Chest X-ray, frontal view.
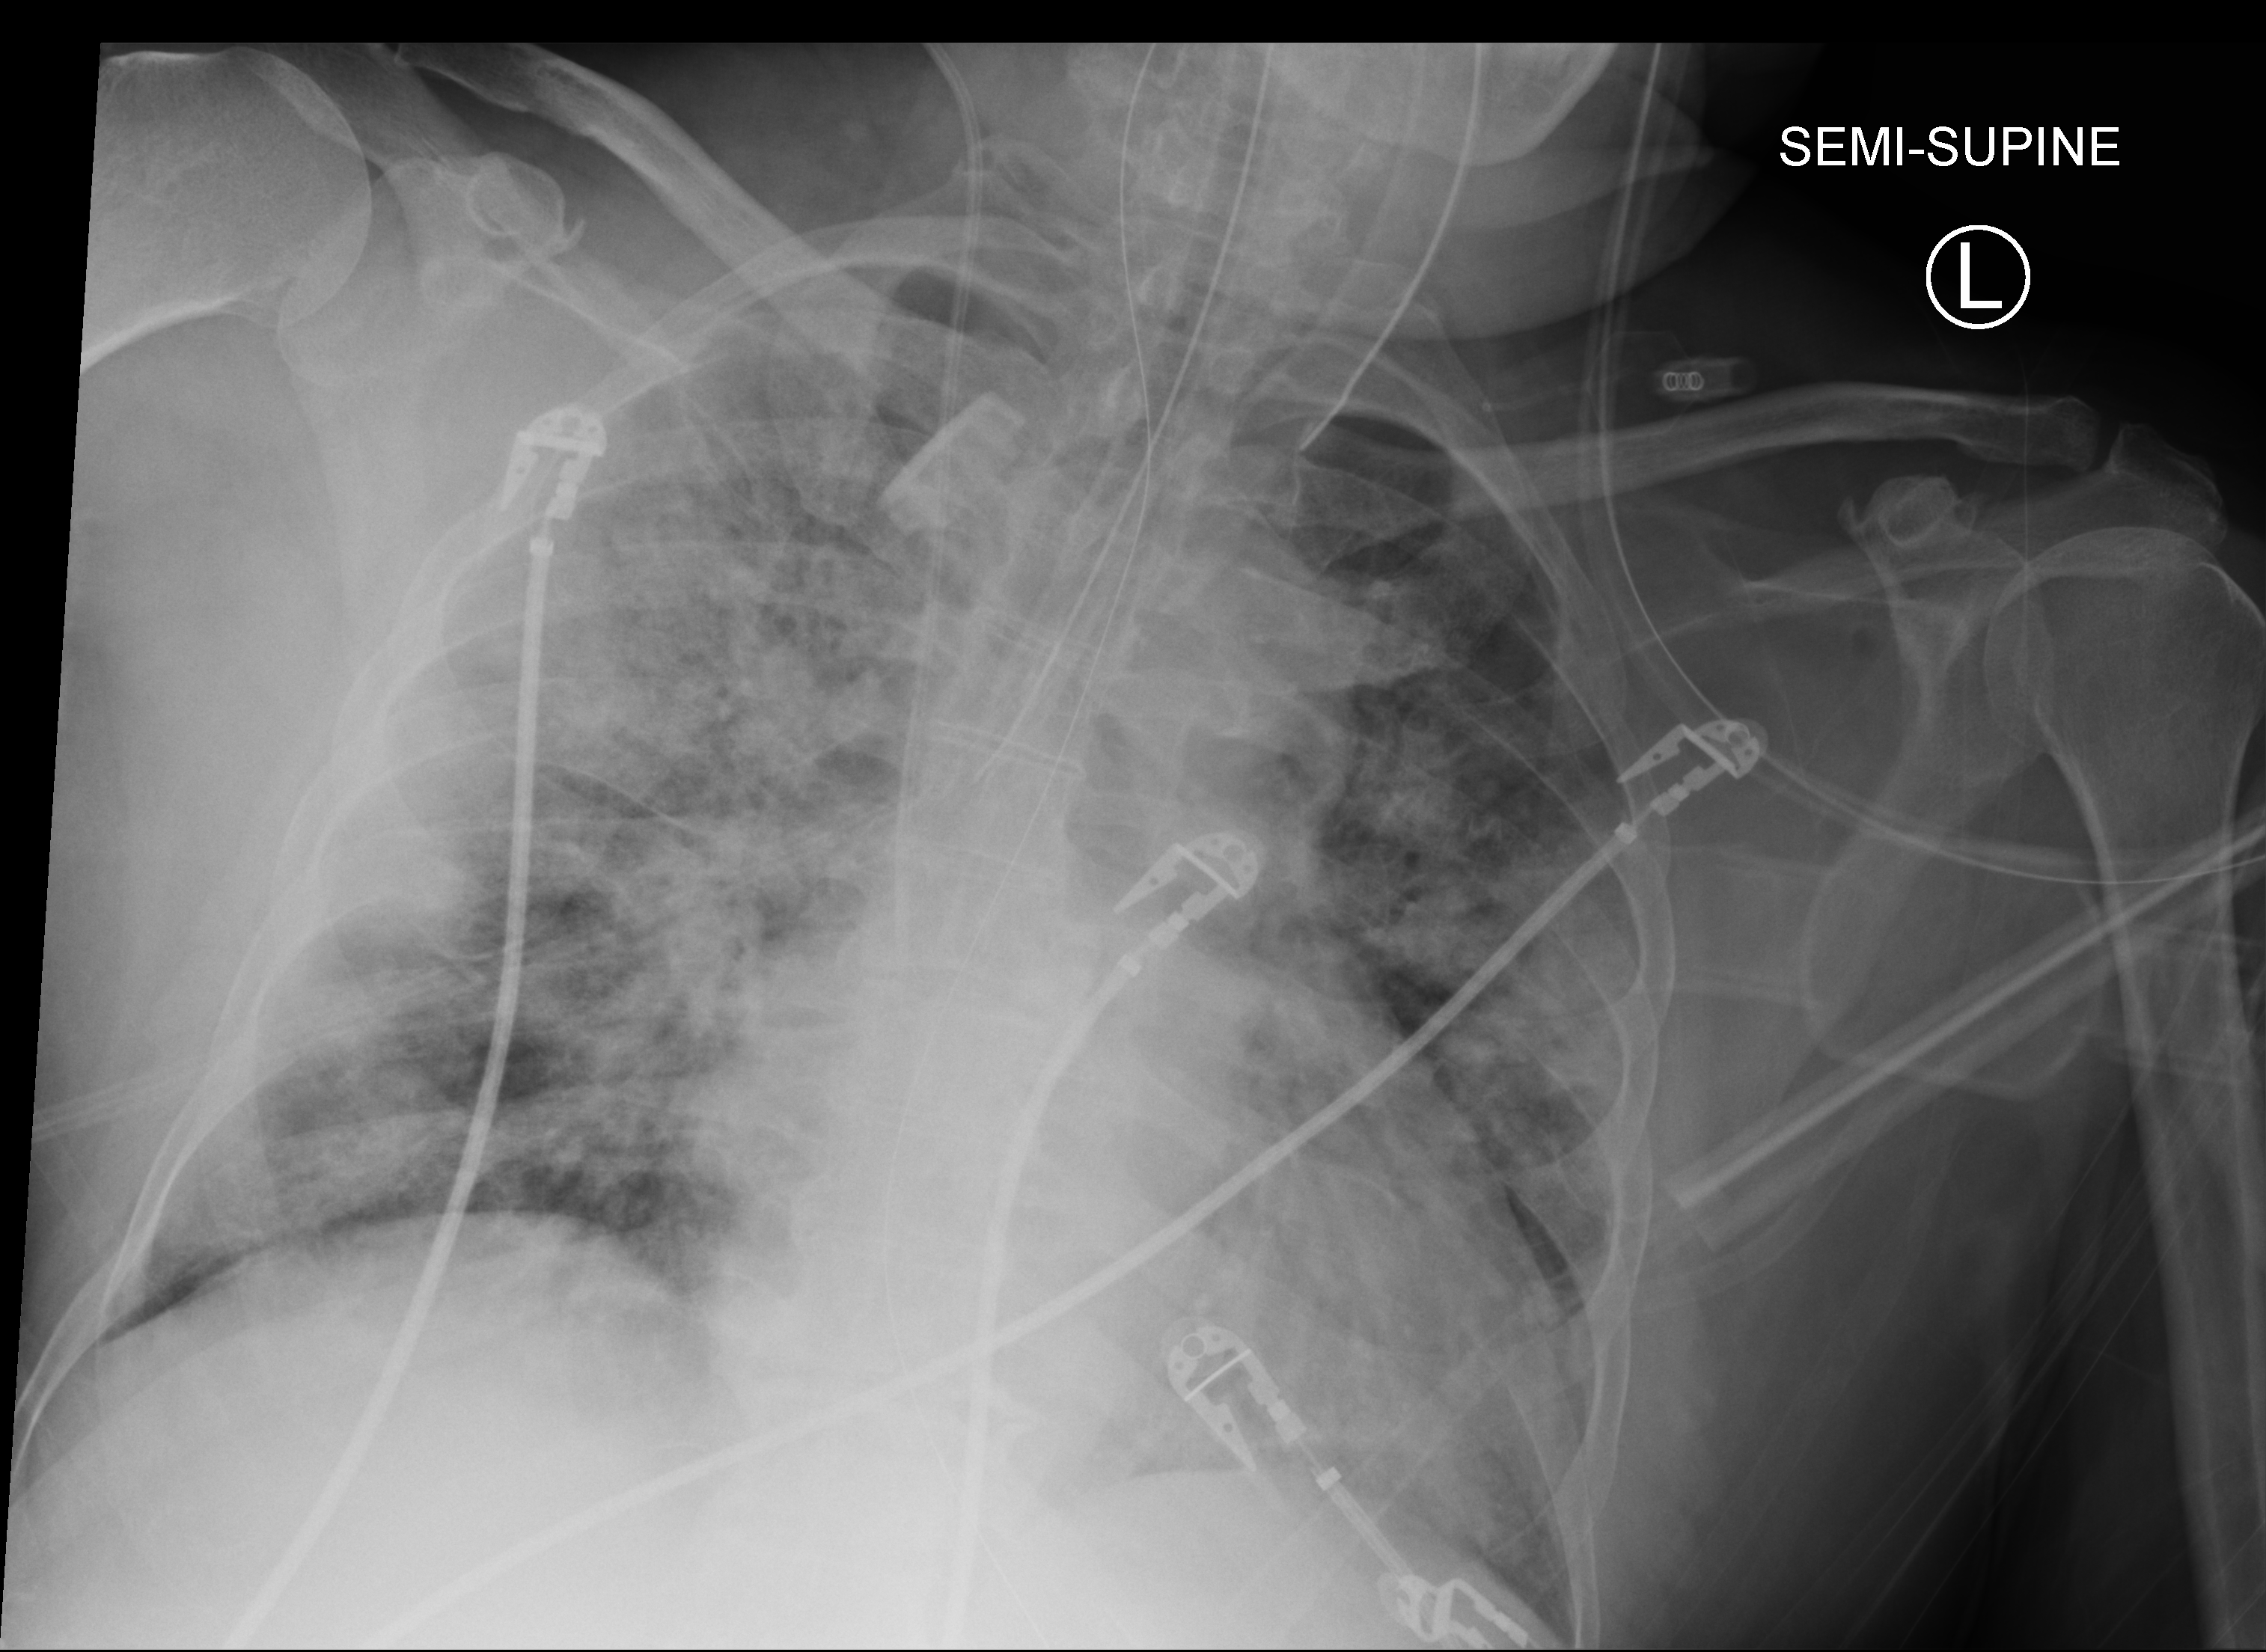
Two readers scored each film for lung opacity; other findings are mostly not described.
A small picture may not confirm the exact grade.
Right lung: mixed opacity, mostly consolidation, involving over 75%. Left lung: mixed opacity, mostly ground-glass, involving over 75%.